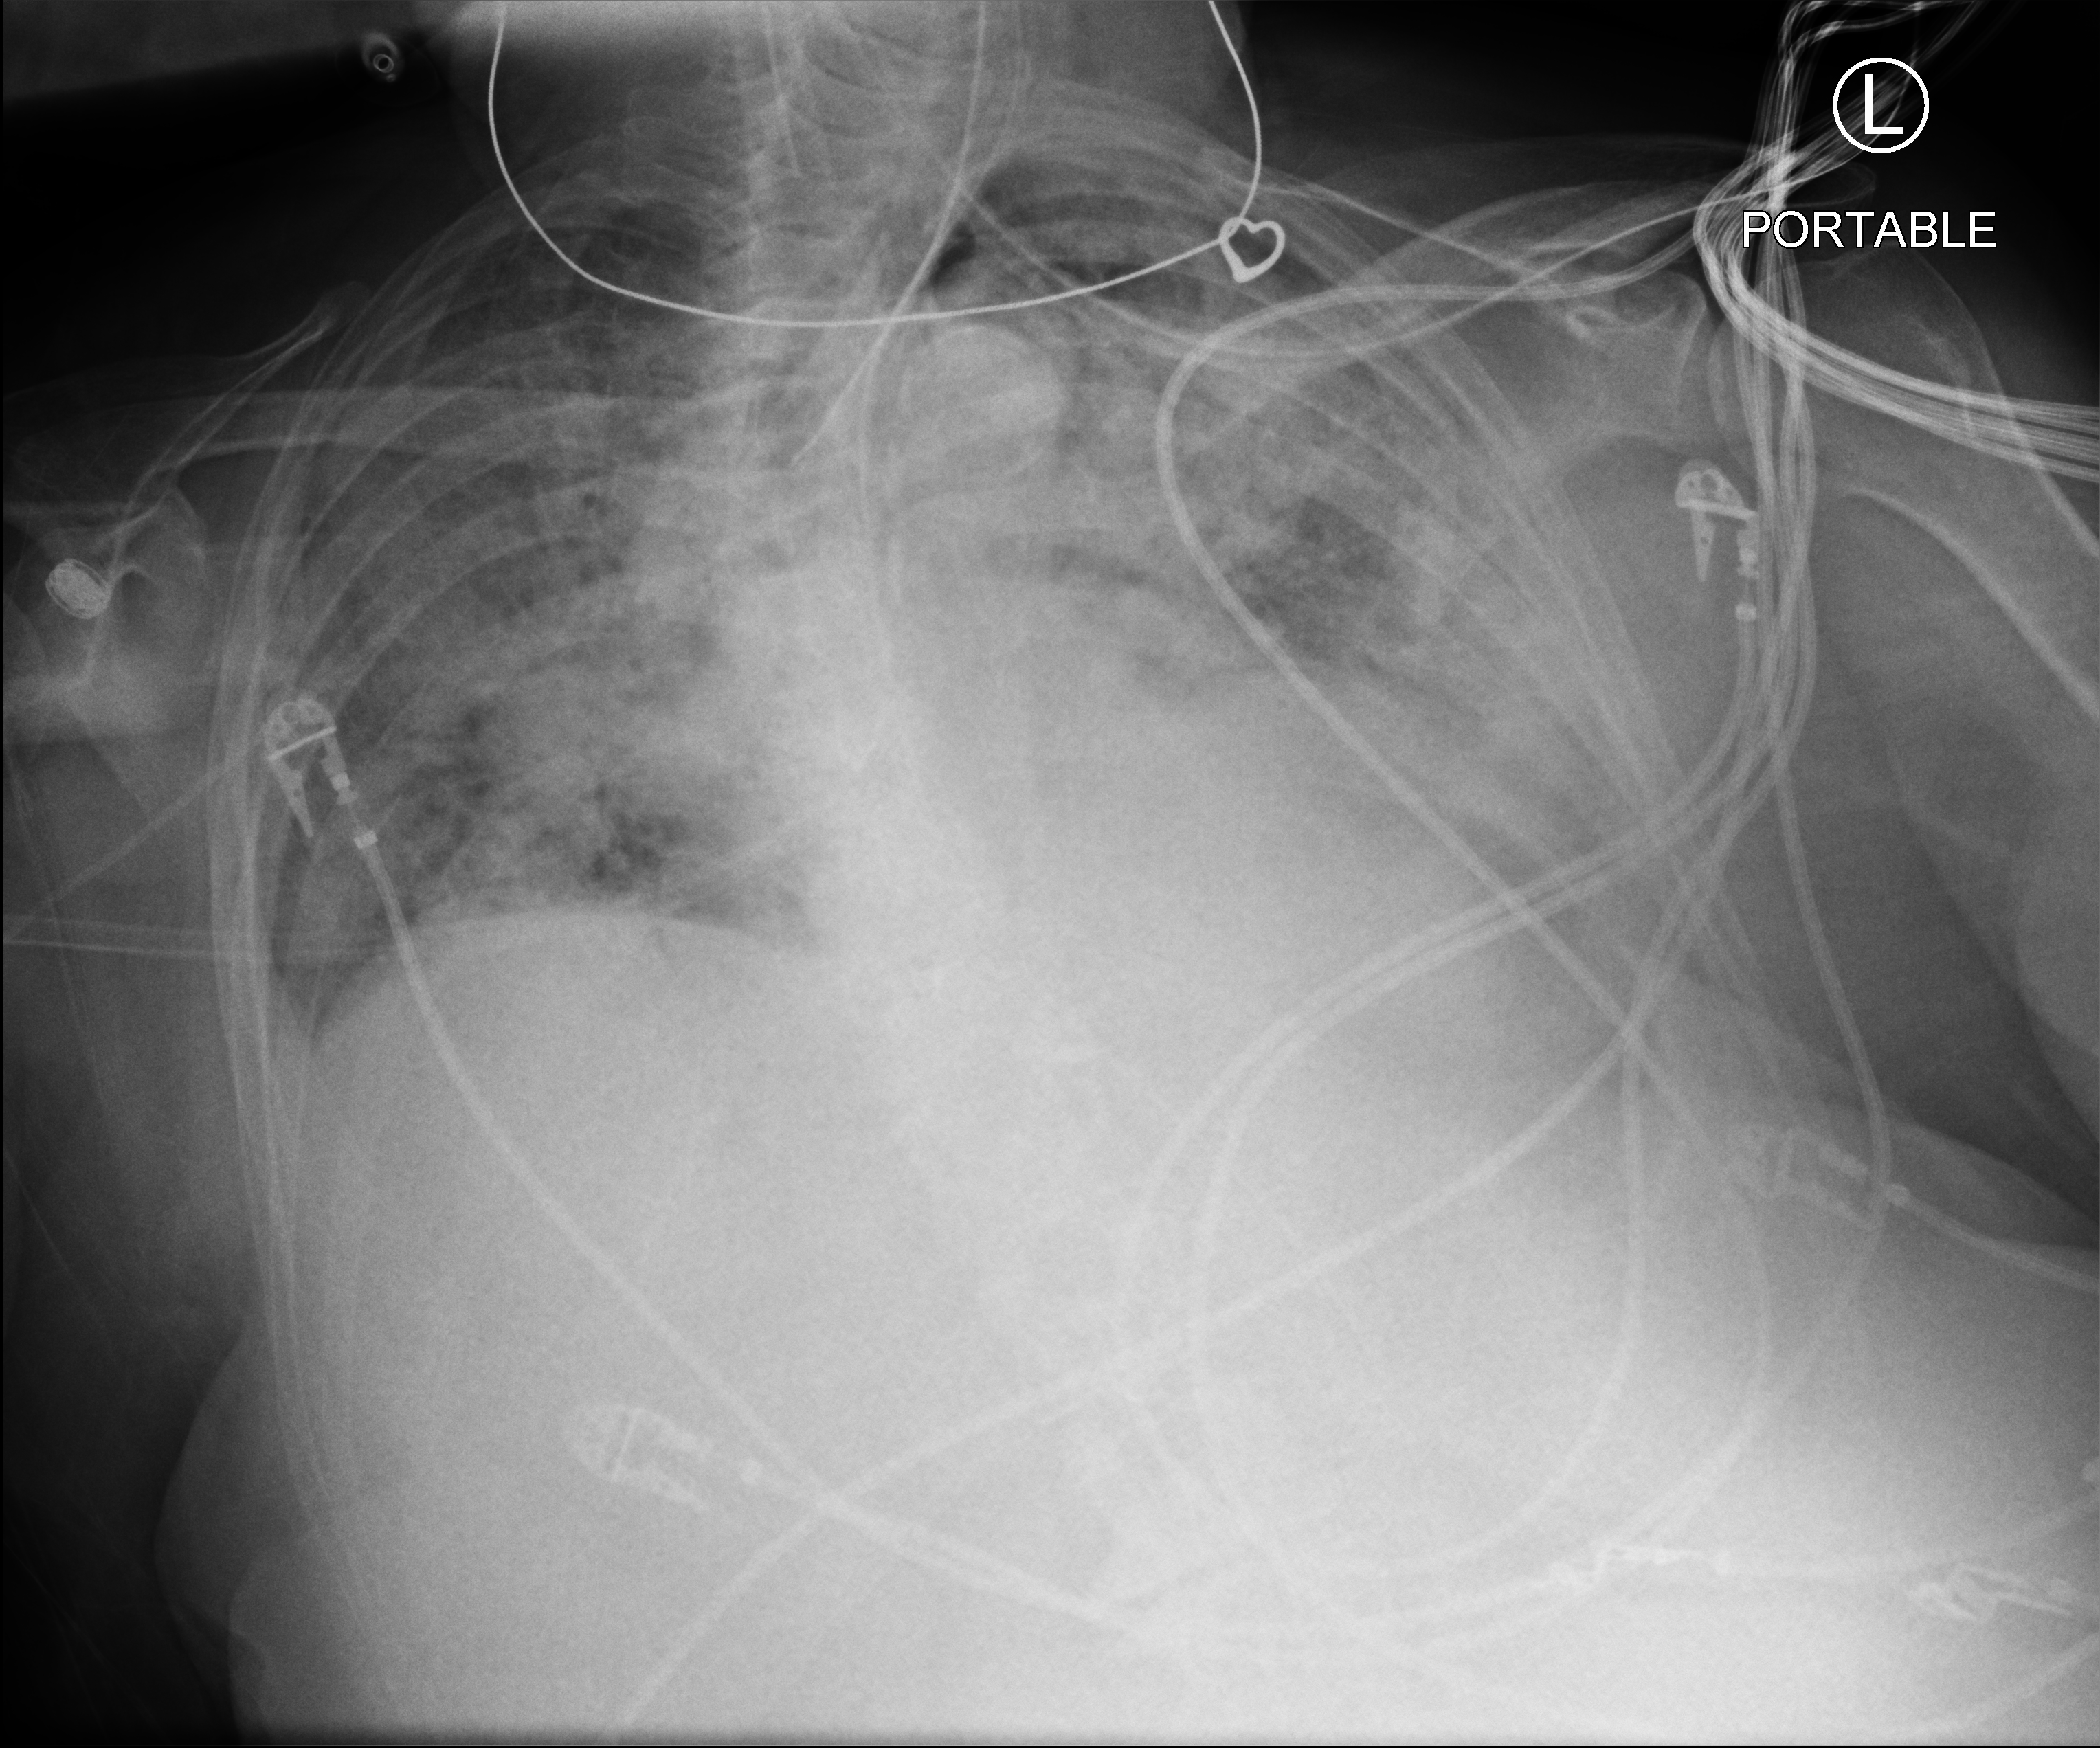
Chest X-ray, frontal view.
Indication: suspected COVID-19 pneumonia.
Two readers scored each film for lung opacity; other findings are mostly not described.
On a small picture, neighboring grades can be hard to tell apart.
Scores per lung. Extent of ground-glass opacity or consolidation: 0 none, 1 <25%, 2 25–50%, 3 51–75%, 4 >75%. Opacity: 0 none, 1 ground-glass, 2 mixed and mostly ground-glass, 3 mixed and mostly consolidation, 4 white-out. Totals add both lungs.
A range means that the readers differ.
Right lung extent 4, opacity 2; left lung extent 4, opacity 3. Mean totals: extent 8 of 8, opacity 5 of 8.